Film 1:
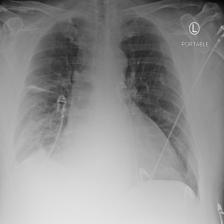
Frontal chest radiograph.
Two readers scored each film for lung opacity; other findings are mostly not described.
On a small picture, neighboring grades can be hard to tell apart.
Right lung: ground-glass opacity, involving up to 50% (readers differ). Left lung: clear to one reader; ground-glass opacity involving under 25% to the other.
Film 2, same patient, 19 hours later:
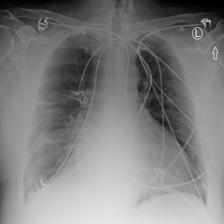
Right lung: ground-glass opacity, involving up to 50% (readers differ). Left lung: clear.
Mean total extent fell from 2 of 8 on the first film to 1.5 on the last.